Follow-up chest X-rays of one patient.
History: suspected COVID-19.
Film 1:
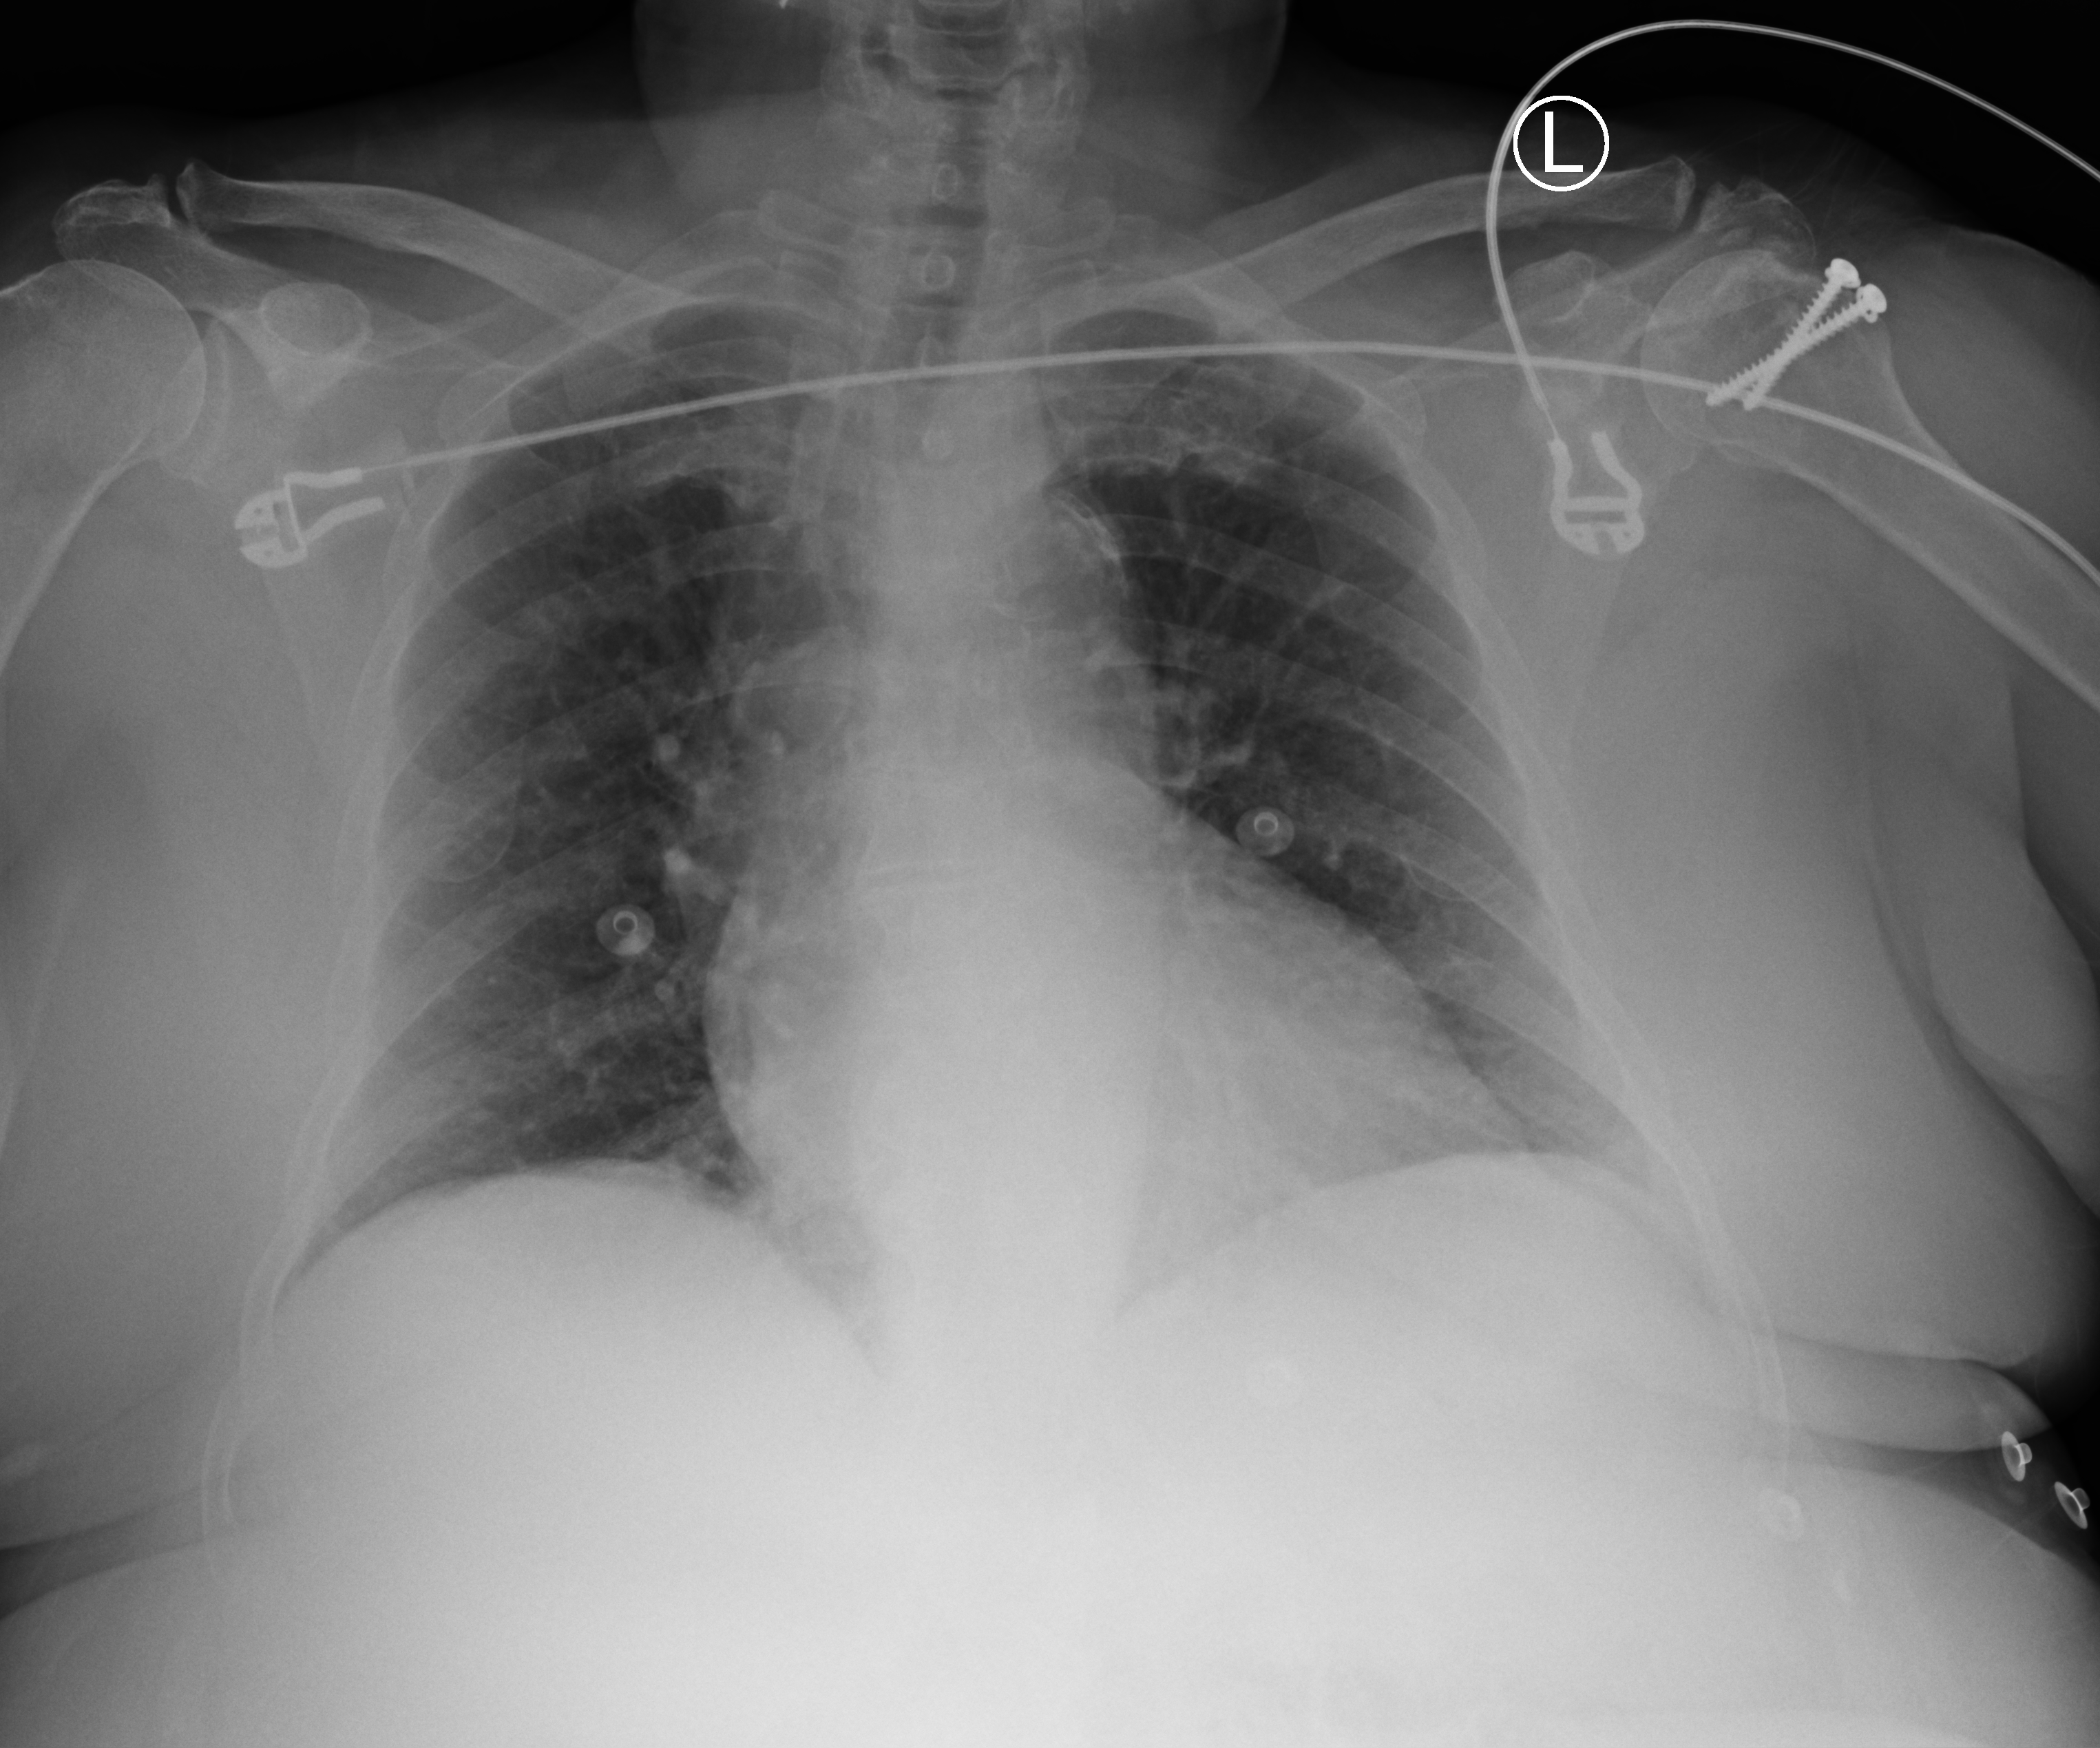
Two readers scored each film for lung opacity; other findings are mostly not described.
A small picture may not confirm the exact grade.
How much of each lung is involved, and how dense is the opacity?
No ground-glass opacity or consolidation in either lung.
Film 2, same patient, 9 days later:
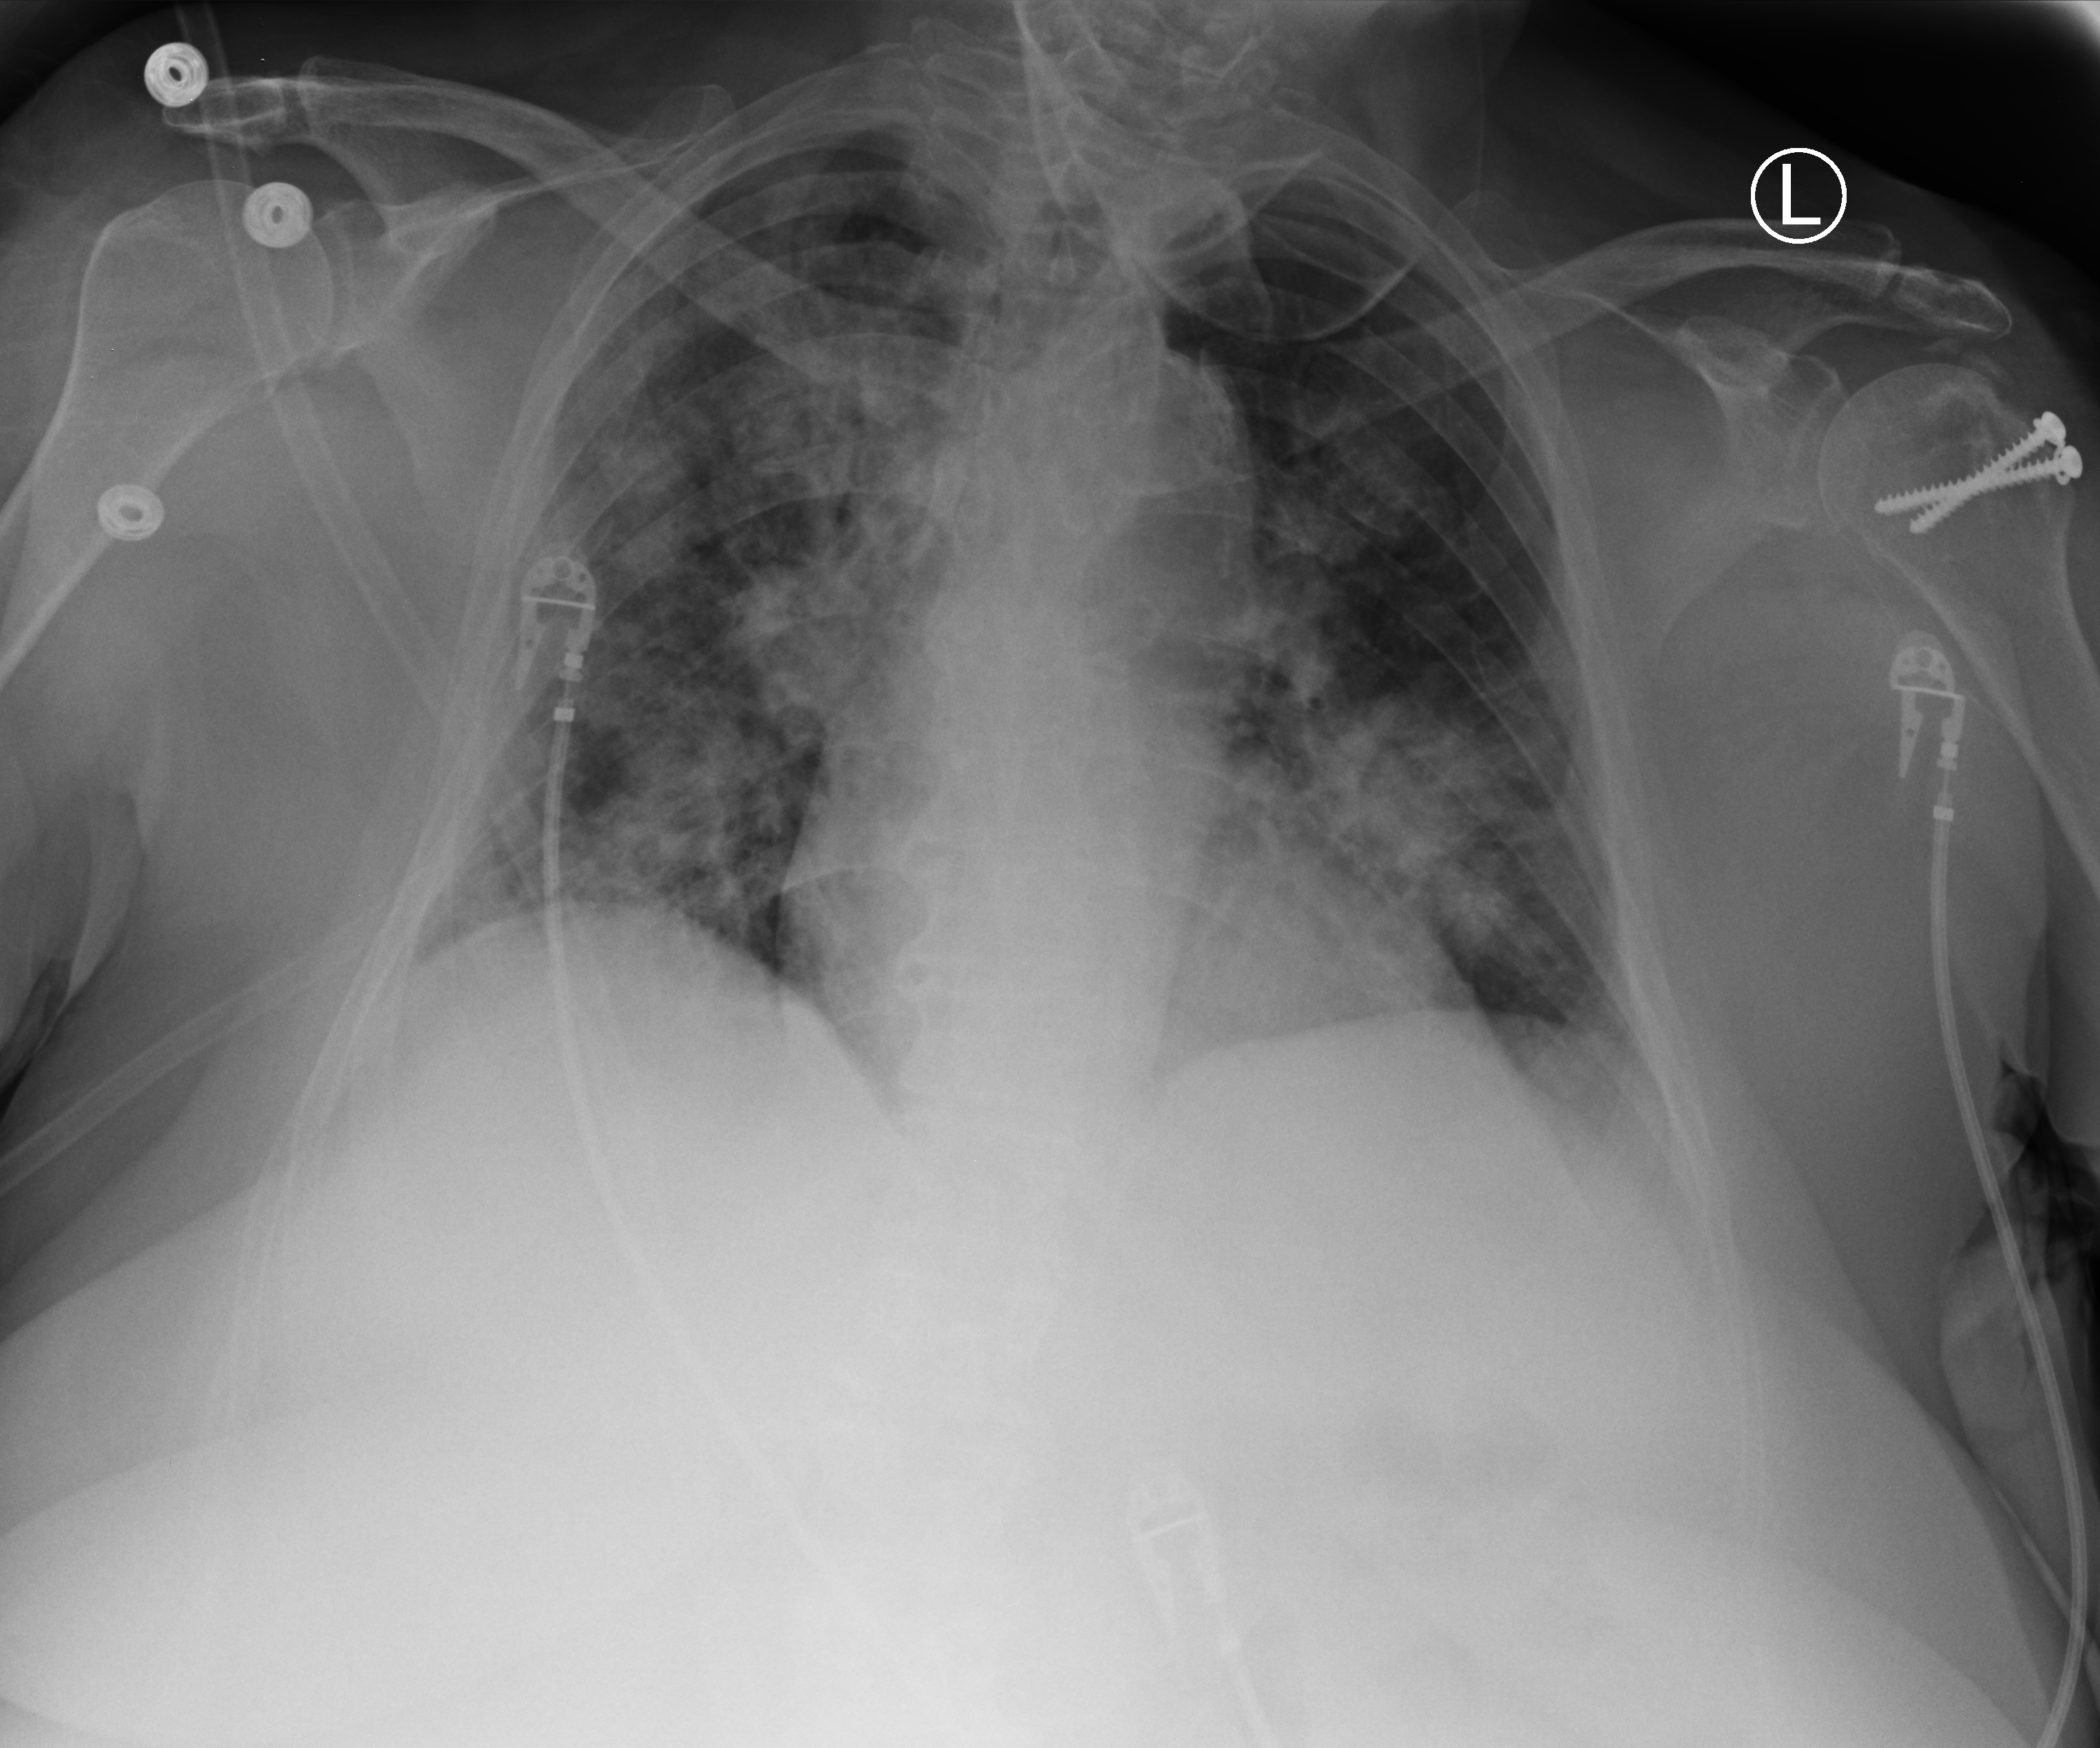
Right lung: mixed opacity, mostly consolidation, involving 51–100% (readers differ). Left lung: mixed opacity, mostly consolidation, involving 25–50%.
Mean total extent rose from 0 of 8 on the first film to 5.5 on the last.